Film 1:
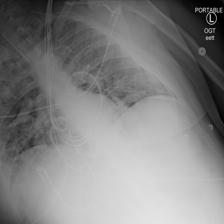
Frontal chest radiograph.
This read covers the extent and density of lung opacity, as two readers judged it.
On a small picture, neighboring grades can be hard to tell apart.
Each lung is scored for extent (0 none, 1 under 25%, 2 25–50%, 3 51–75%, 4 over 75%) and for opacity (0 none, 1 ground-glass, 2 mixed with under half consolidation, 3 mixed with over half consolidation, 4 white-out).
Reader 1: extent right 4, left 4 (total 8); opacity right 3, left 2 (total 5).
Reader 2: extent right 4, left 4 (total 8); opacity right 3, left 2 (total 5).
Note: lateral right lung not included.
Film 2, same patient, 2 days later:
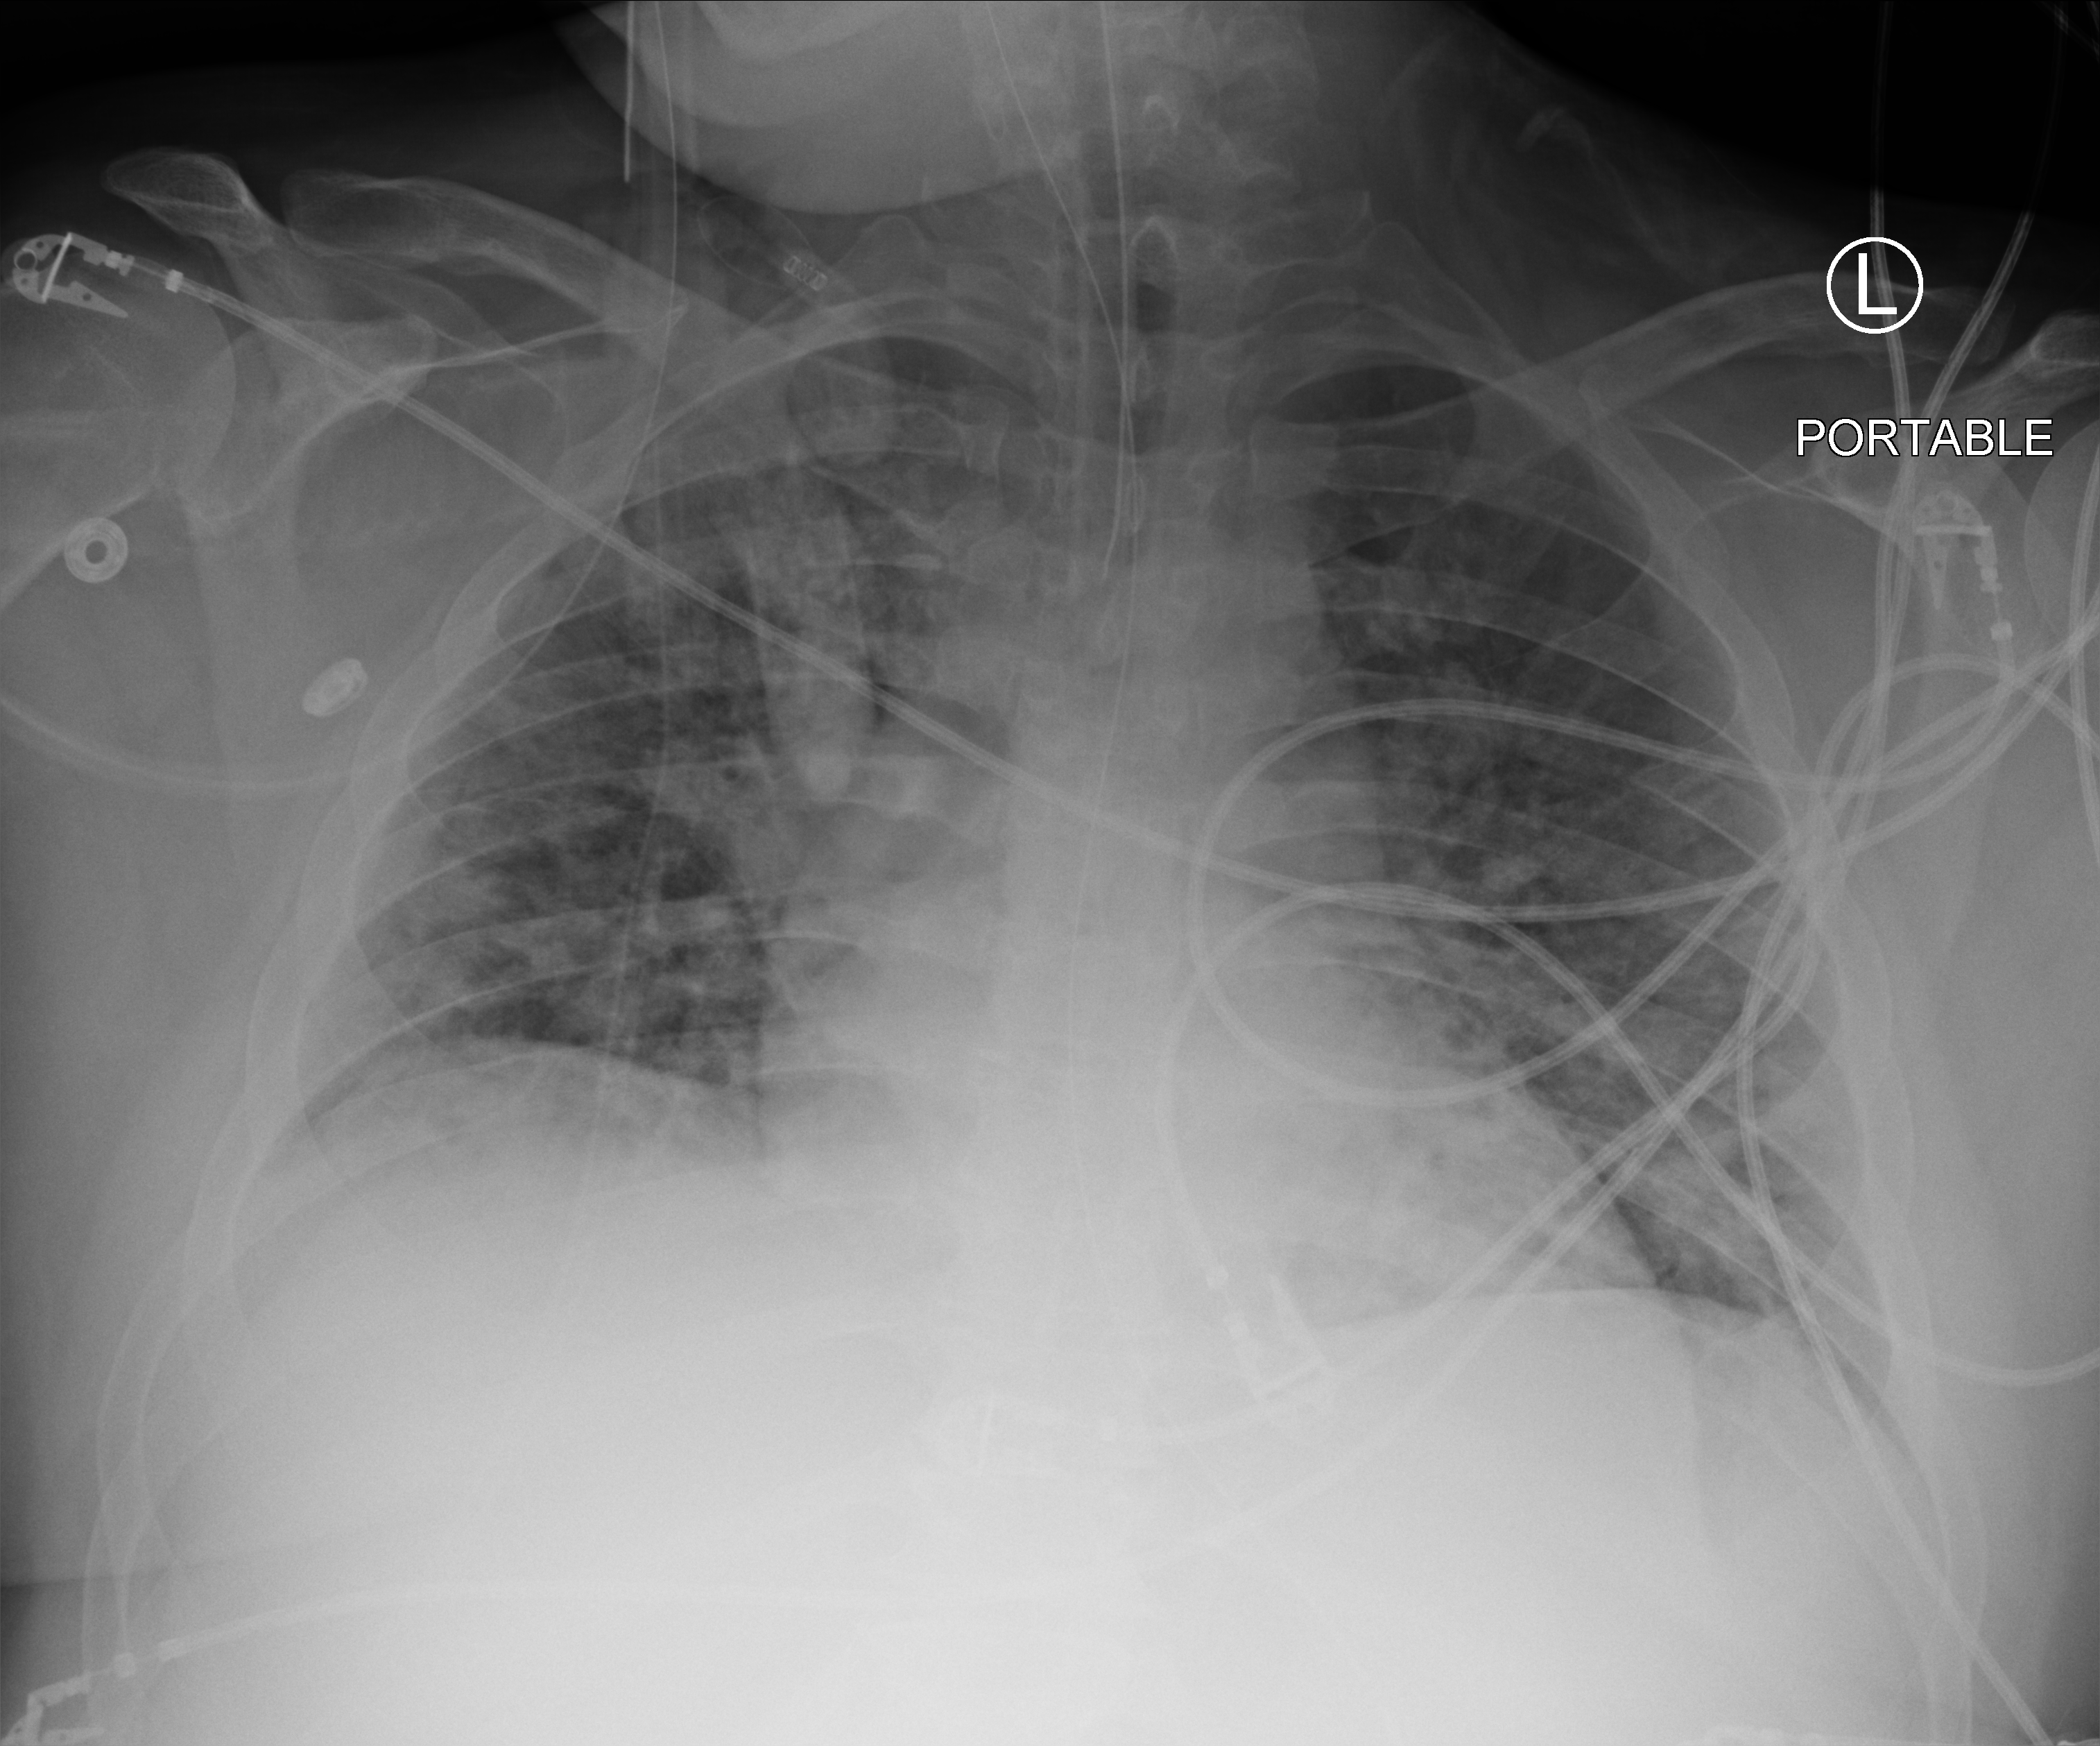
Reader 1: extent right 4, left 4 (total 8); opacity right 2, left 2 (total 4).
Reader 2: extent right 4, left 3 (total 7); opacity right 2, left 2 (total 4).
Note: rotated film.
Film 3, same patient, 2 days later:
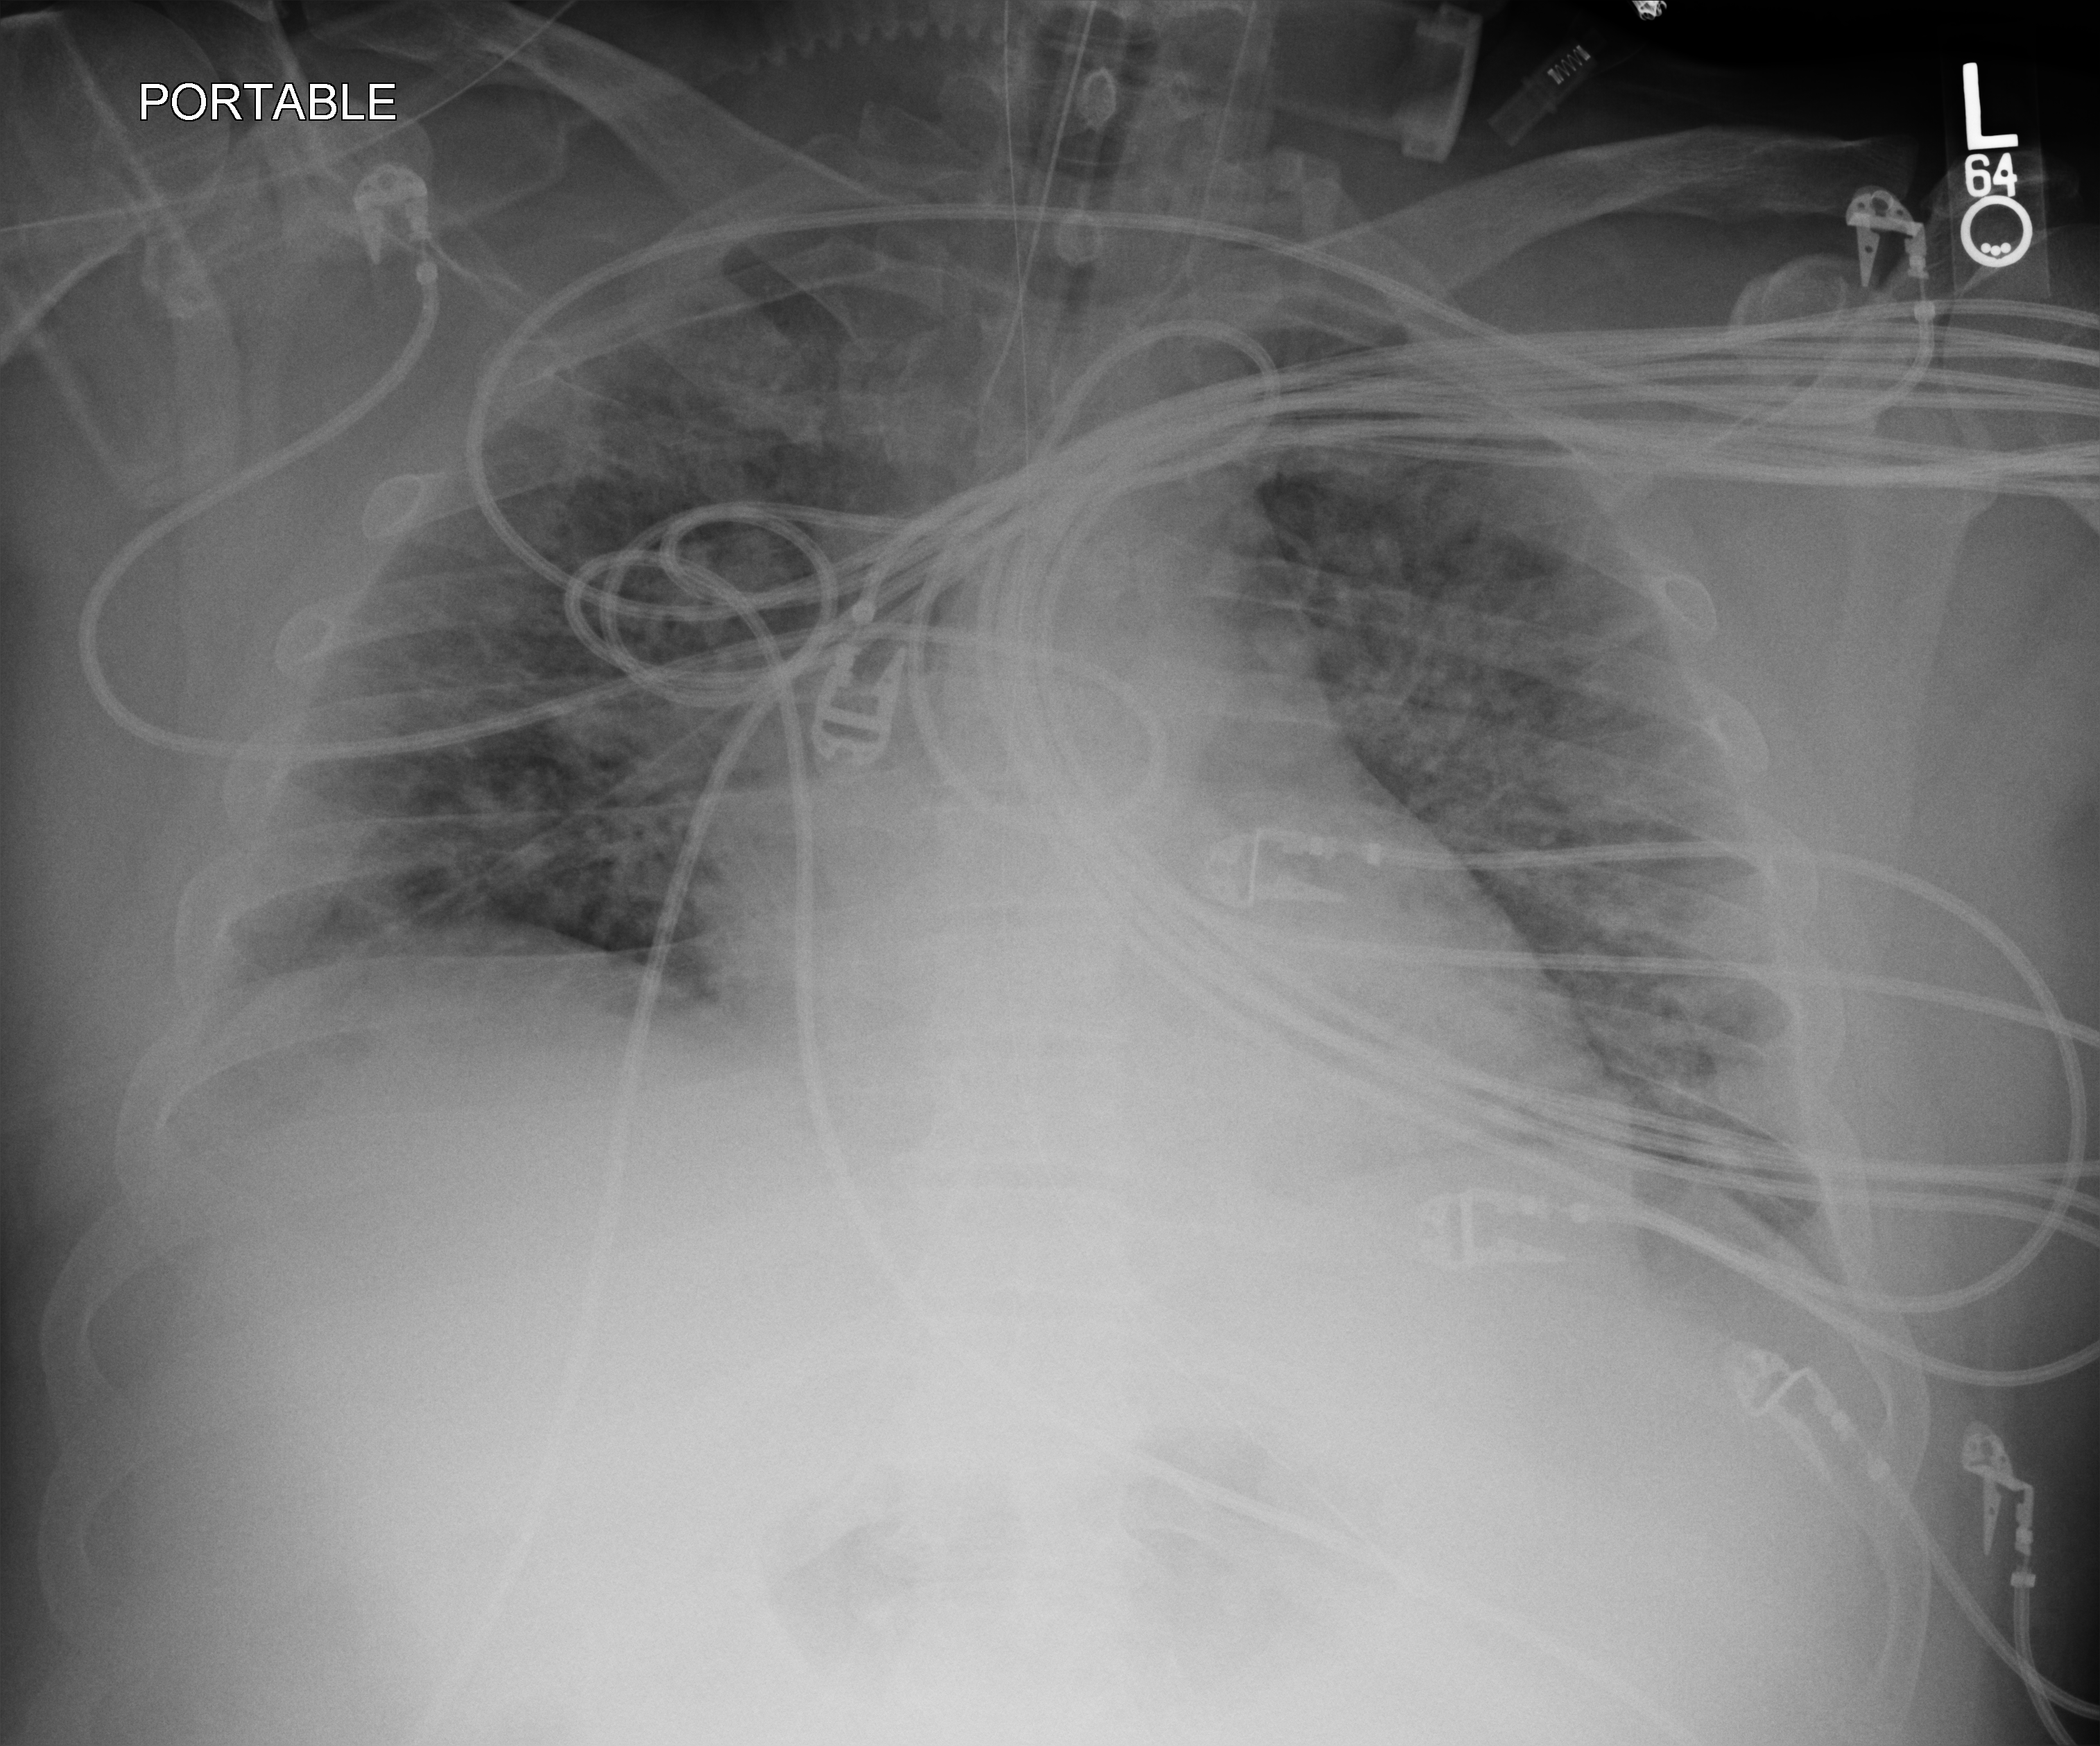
Reader 1: extent right 3, left 4 (total 7); opacity right 2, left 2 (total 4).
Reader 2: extent right 4, left 4 (total 8); opacity right 2, left 2 (total 4).
Mean total extent fell from 8 of 8 on the first film to 7.5 on the last.